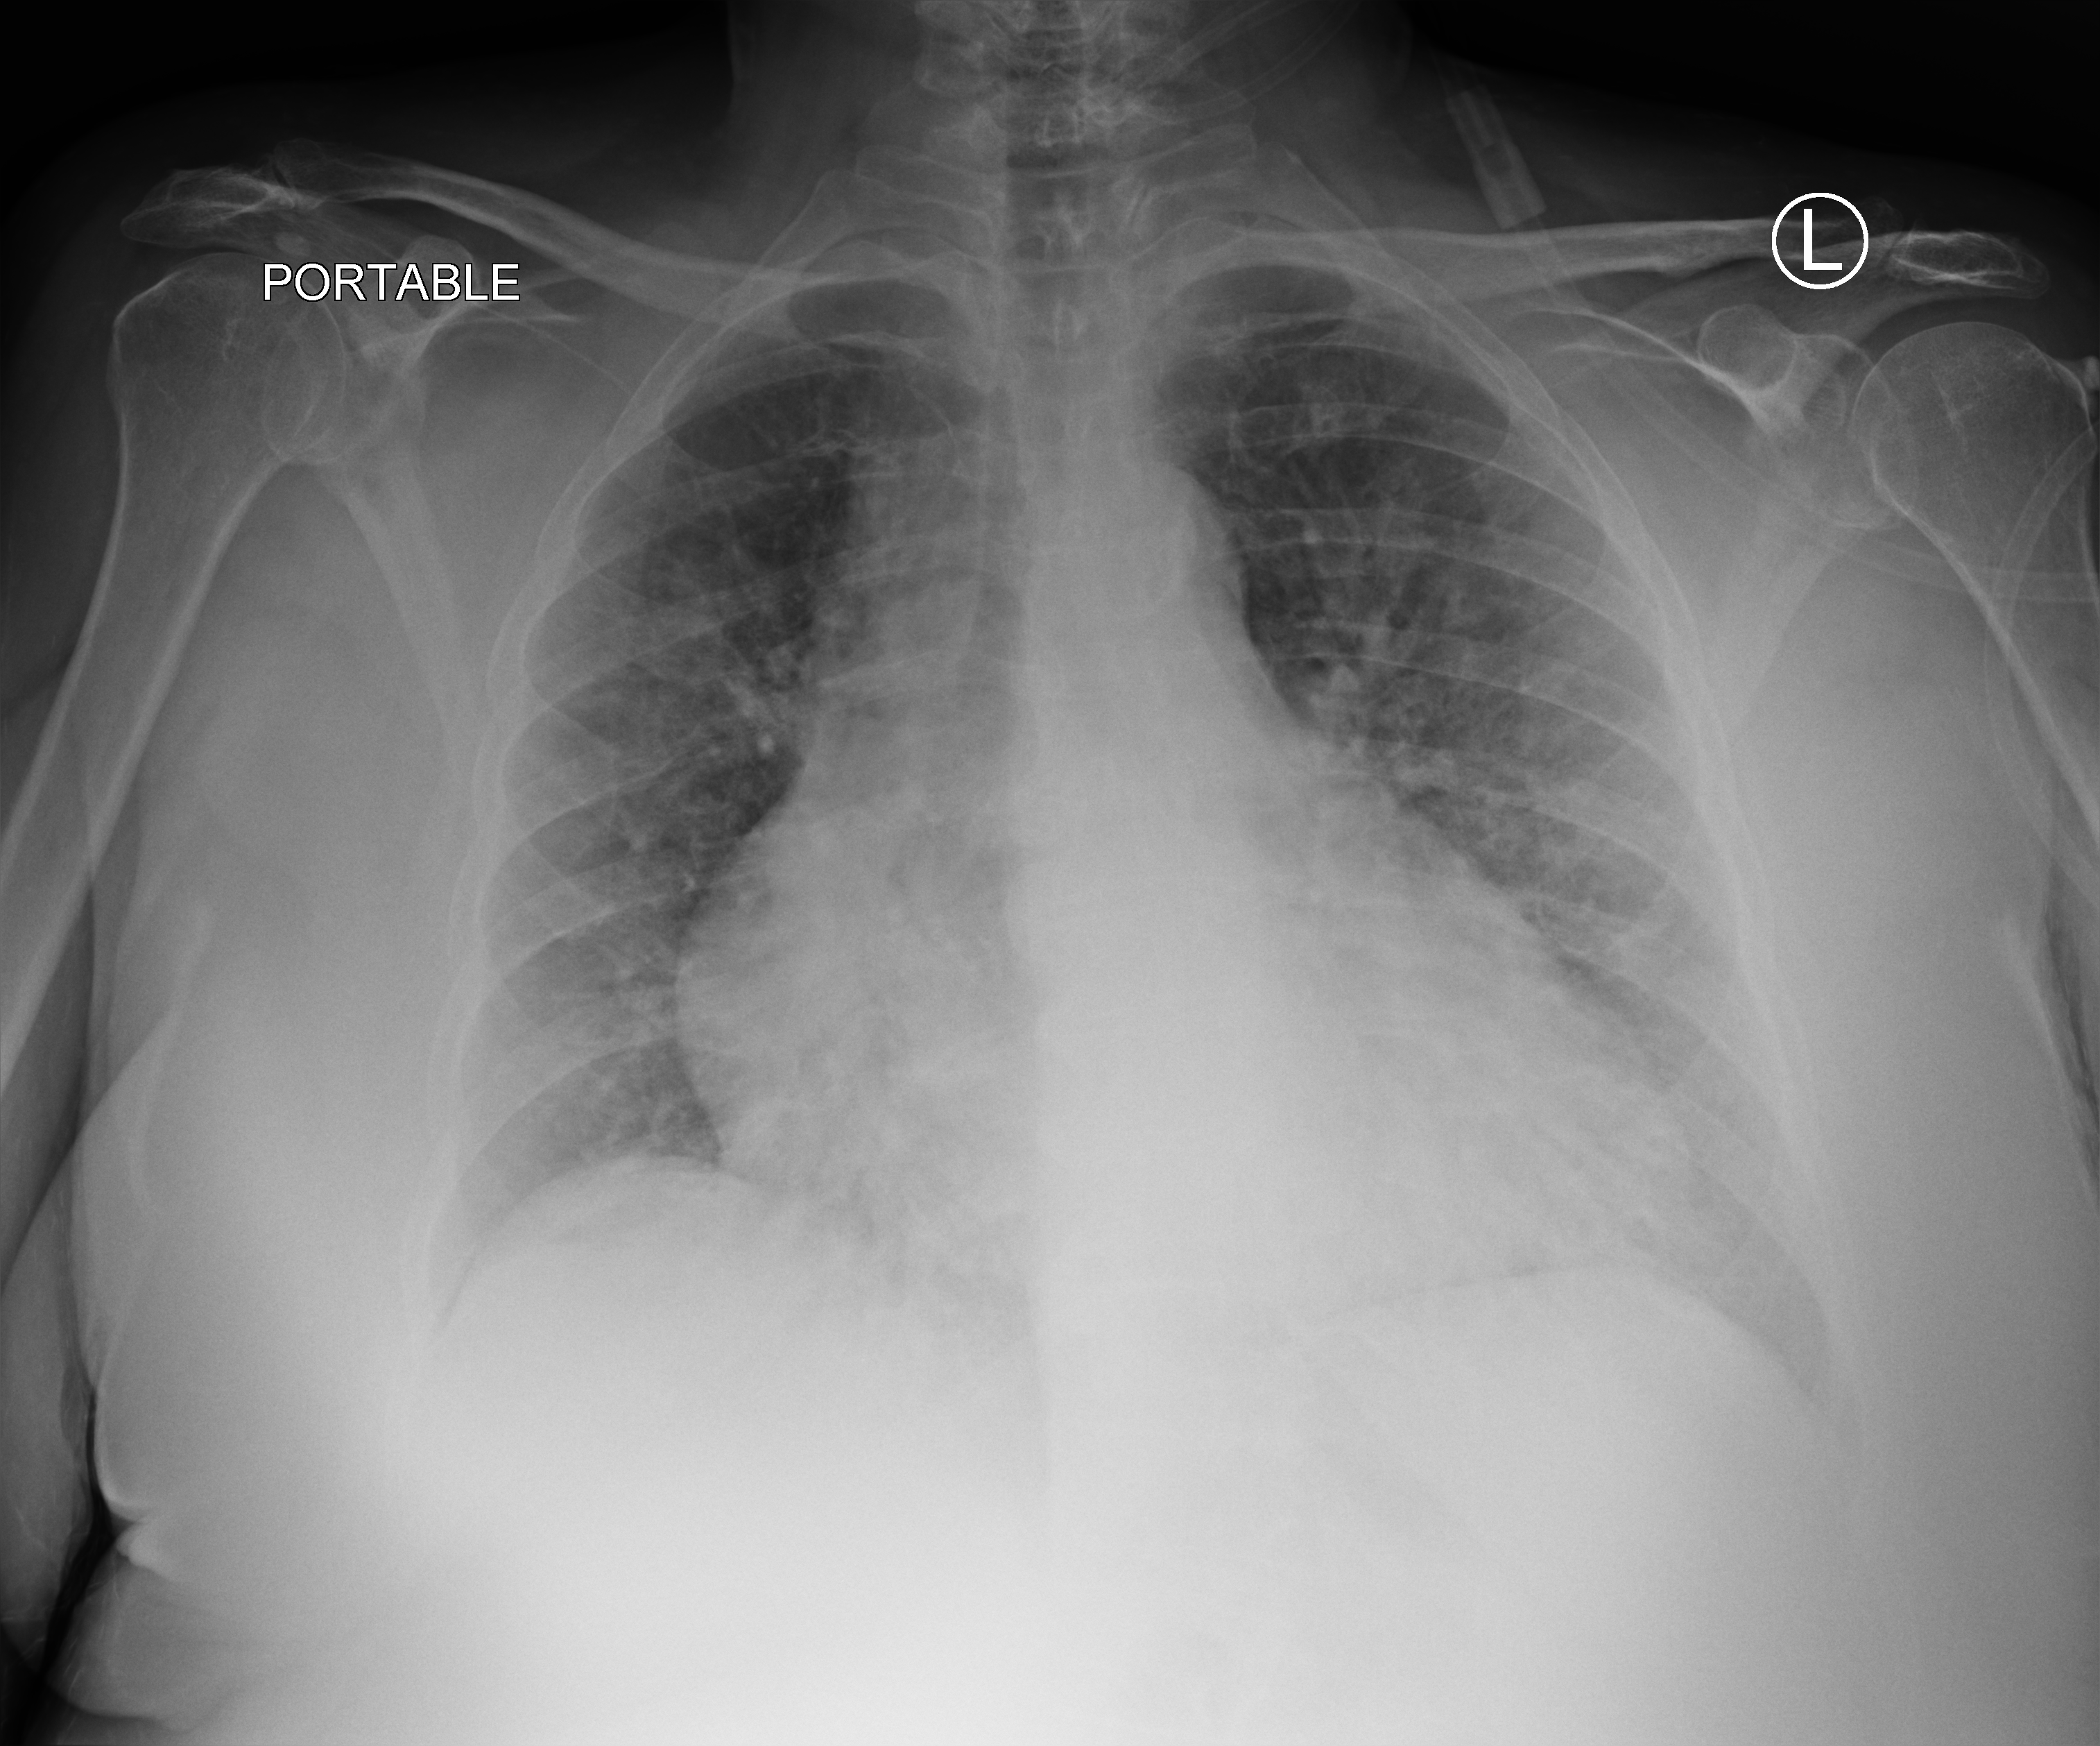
Chest X-ray, frontal view.
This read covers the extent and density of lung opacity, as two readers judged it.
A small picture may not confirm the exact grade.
Right lung: clear. Left lung: clear to one reader; ground-glass opacity involving under 25% to the other.